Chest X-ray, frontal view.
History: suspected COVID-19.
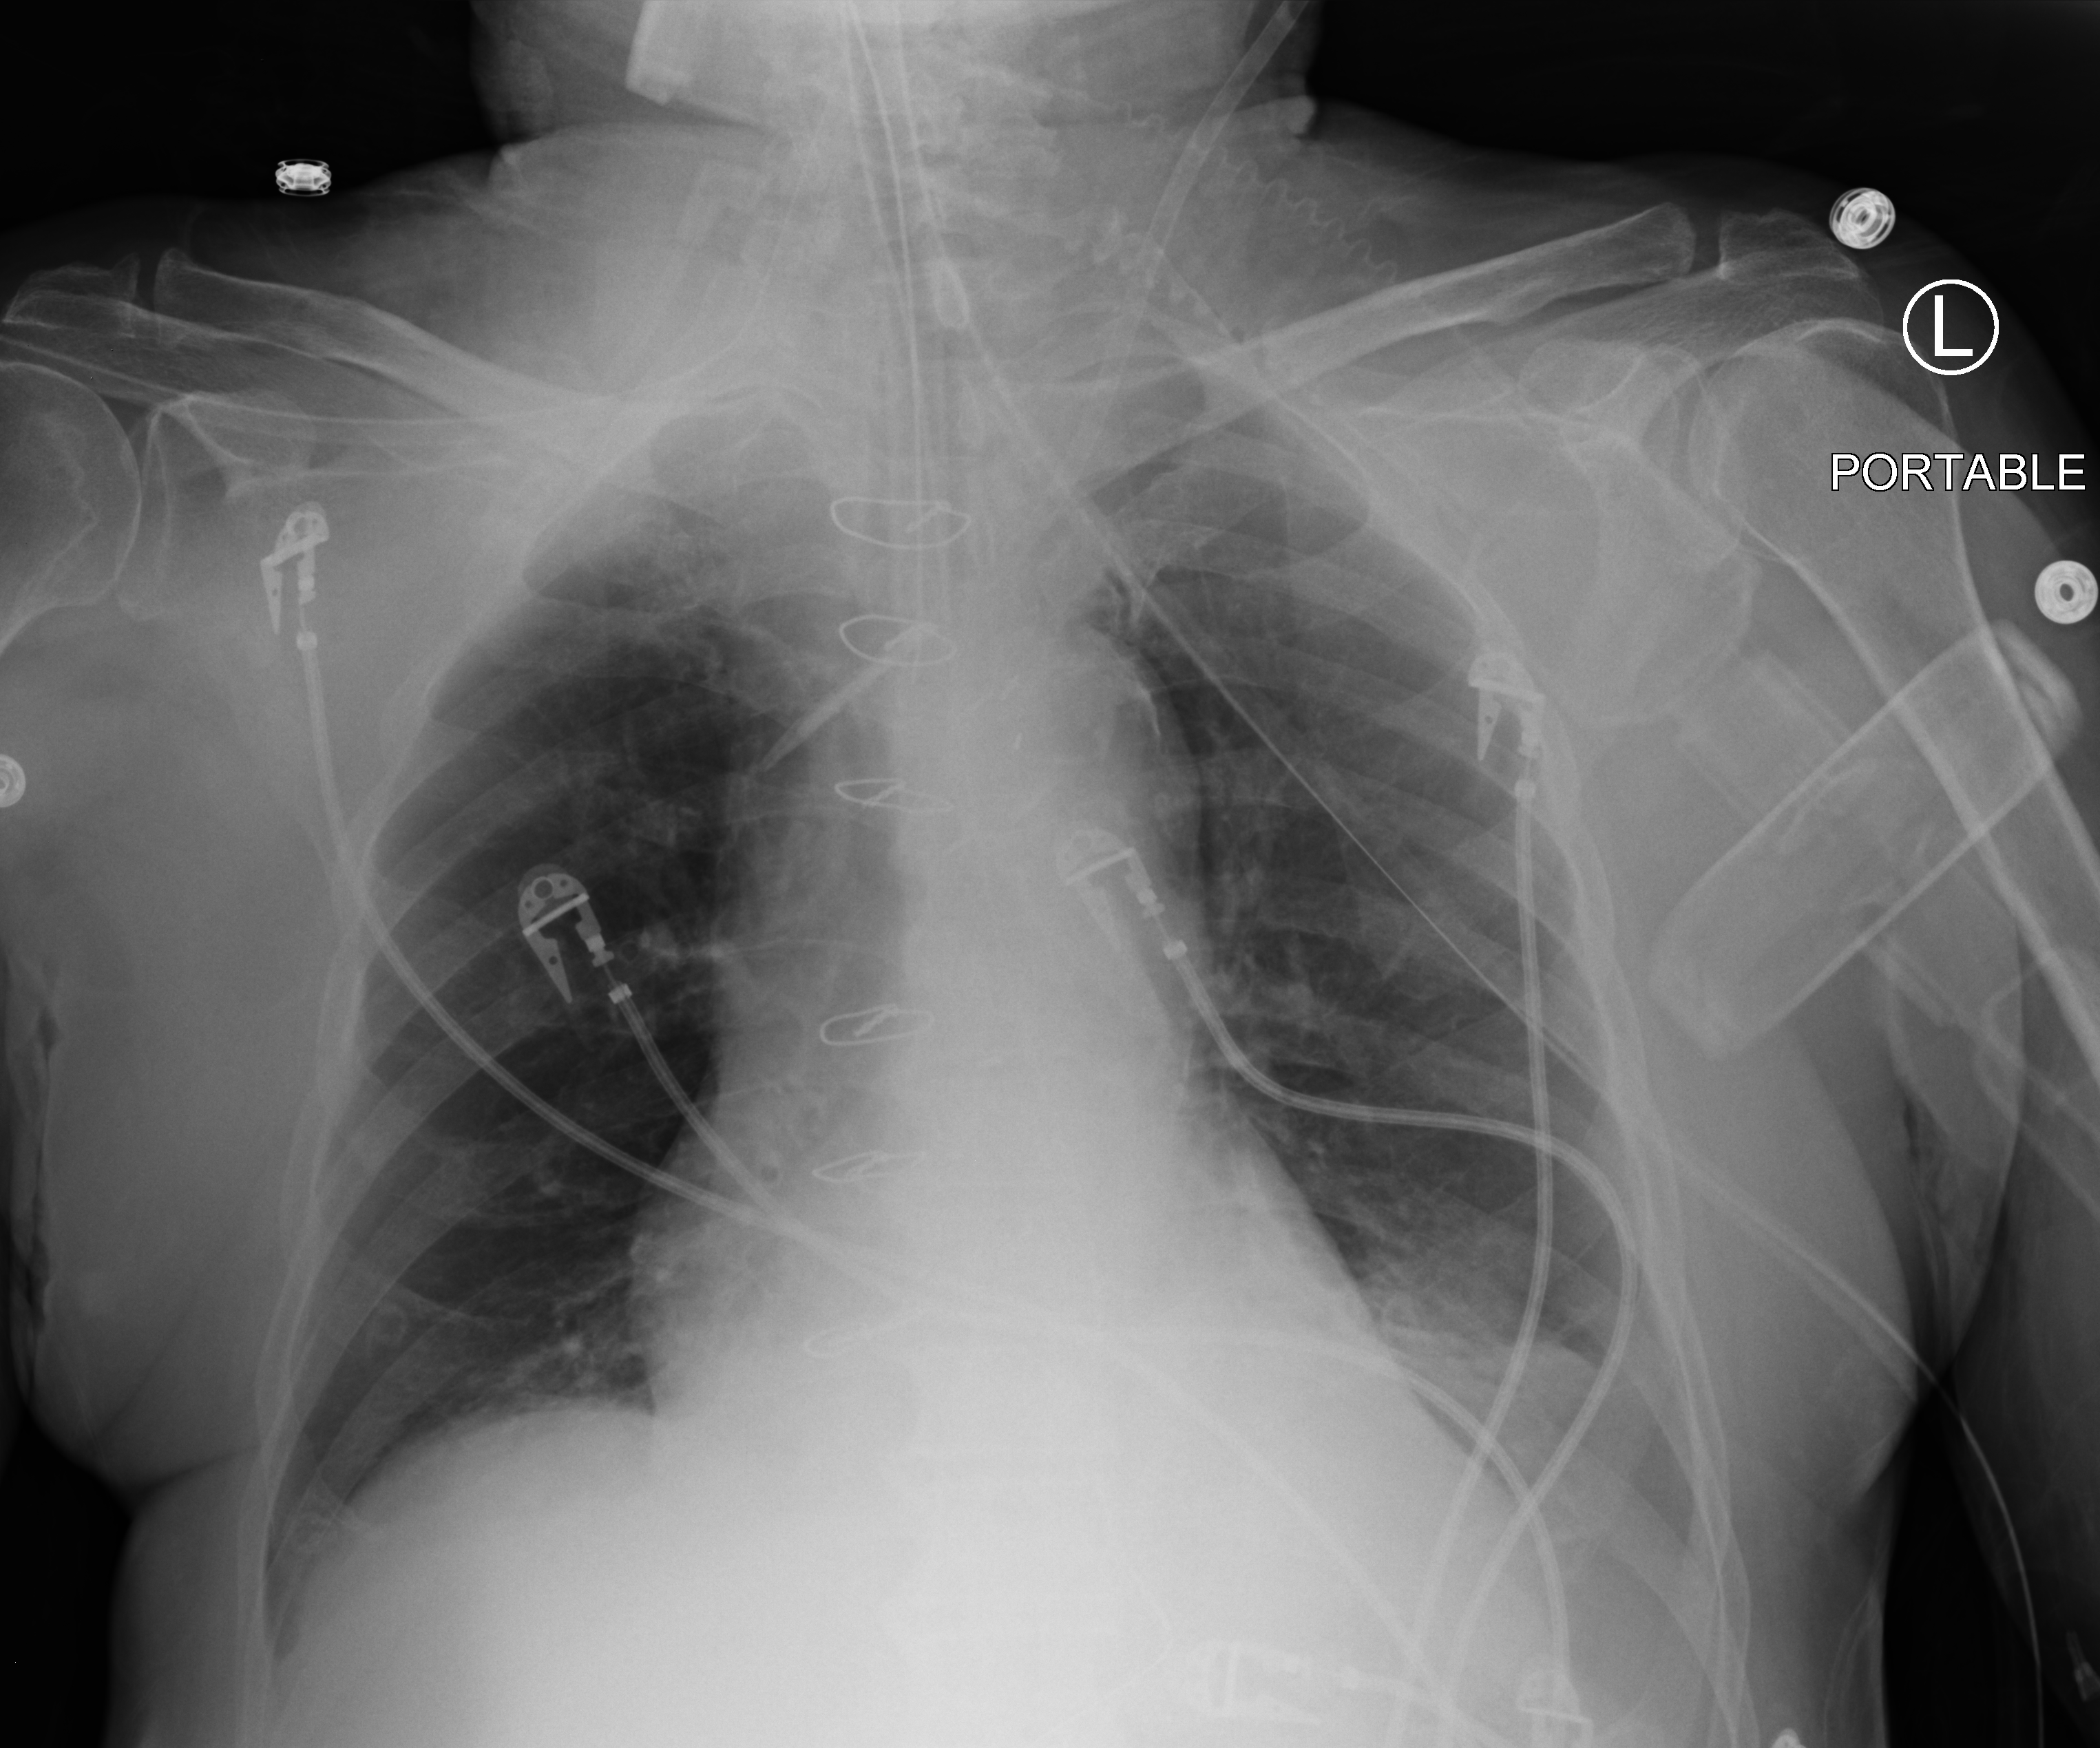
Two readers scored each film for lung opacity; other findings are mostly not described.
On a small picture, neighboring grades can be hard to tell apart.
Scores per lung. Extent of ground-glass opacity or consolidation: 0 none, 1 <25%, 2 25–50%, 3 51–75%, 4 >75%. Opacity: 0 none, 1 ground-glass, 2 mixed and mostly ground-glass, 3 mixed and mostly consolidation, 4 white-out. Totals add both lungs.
Reader 1: extent right 0, left 1 (total 1); opacity right 0, left 2 (total 2).
Reader 2: extent right 0, left 1 (total 1); opacity right 0, left 2 (total 2).